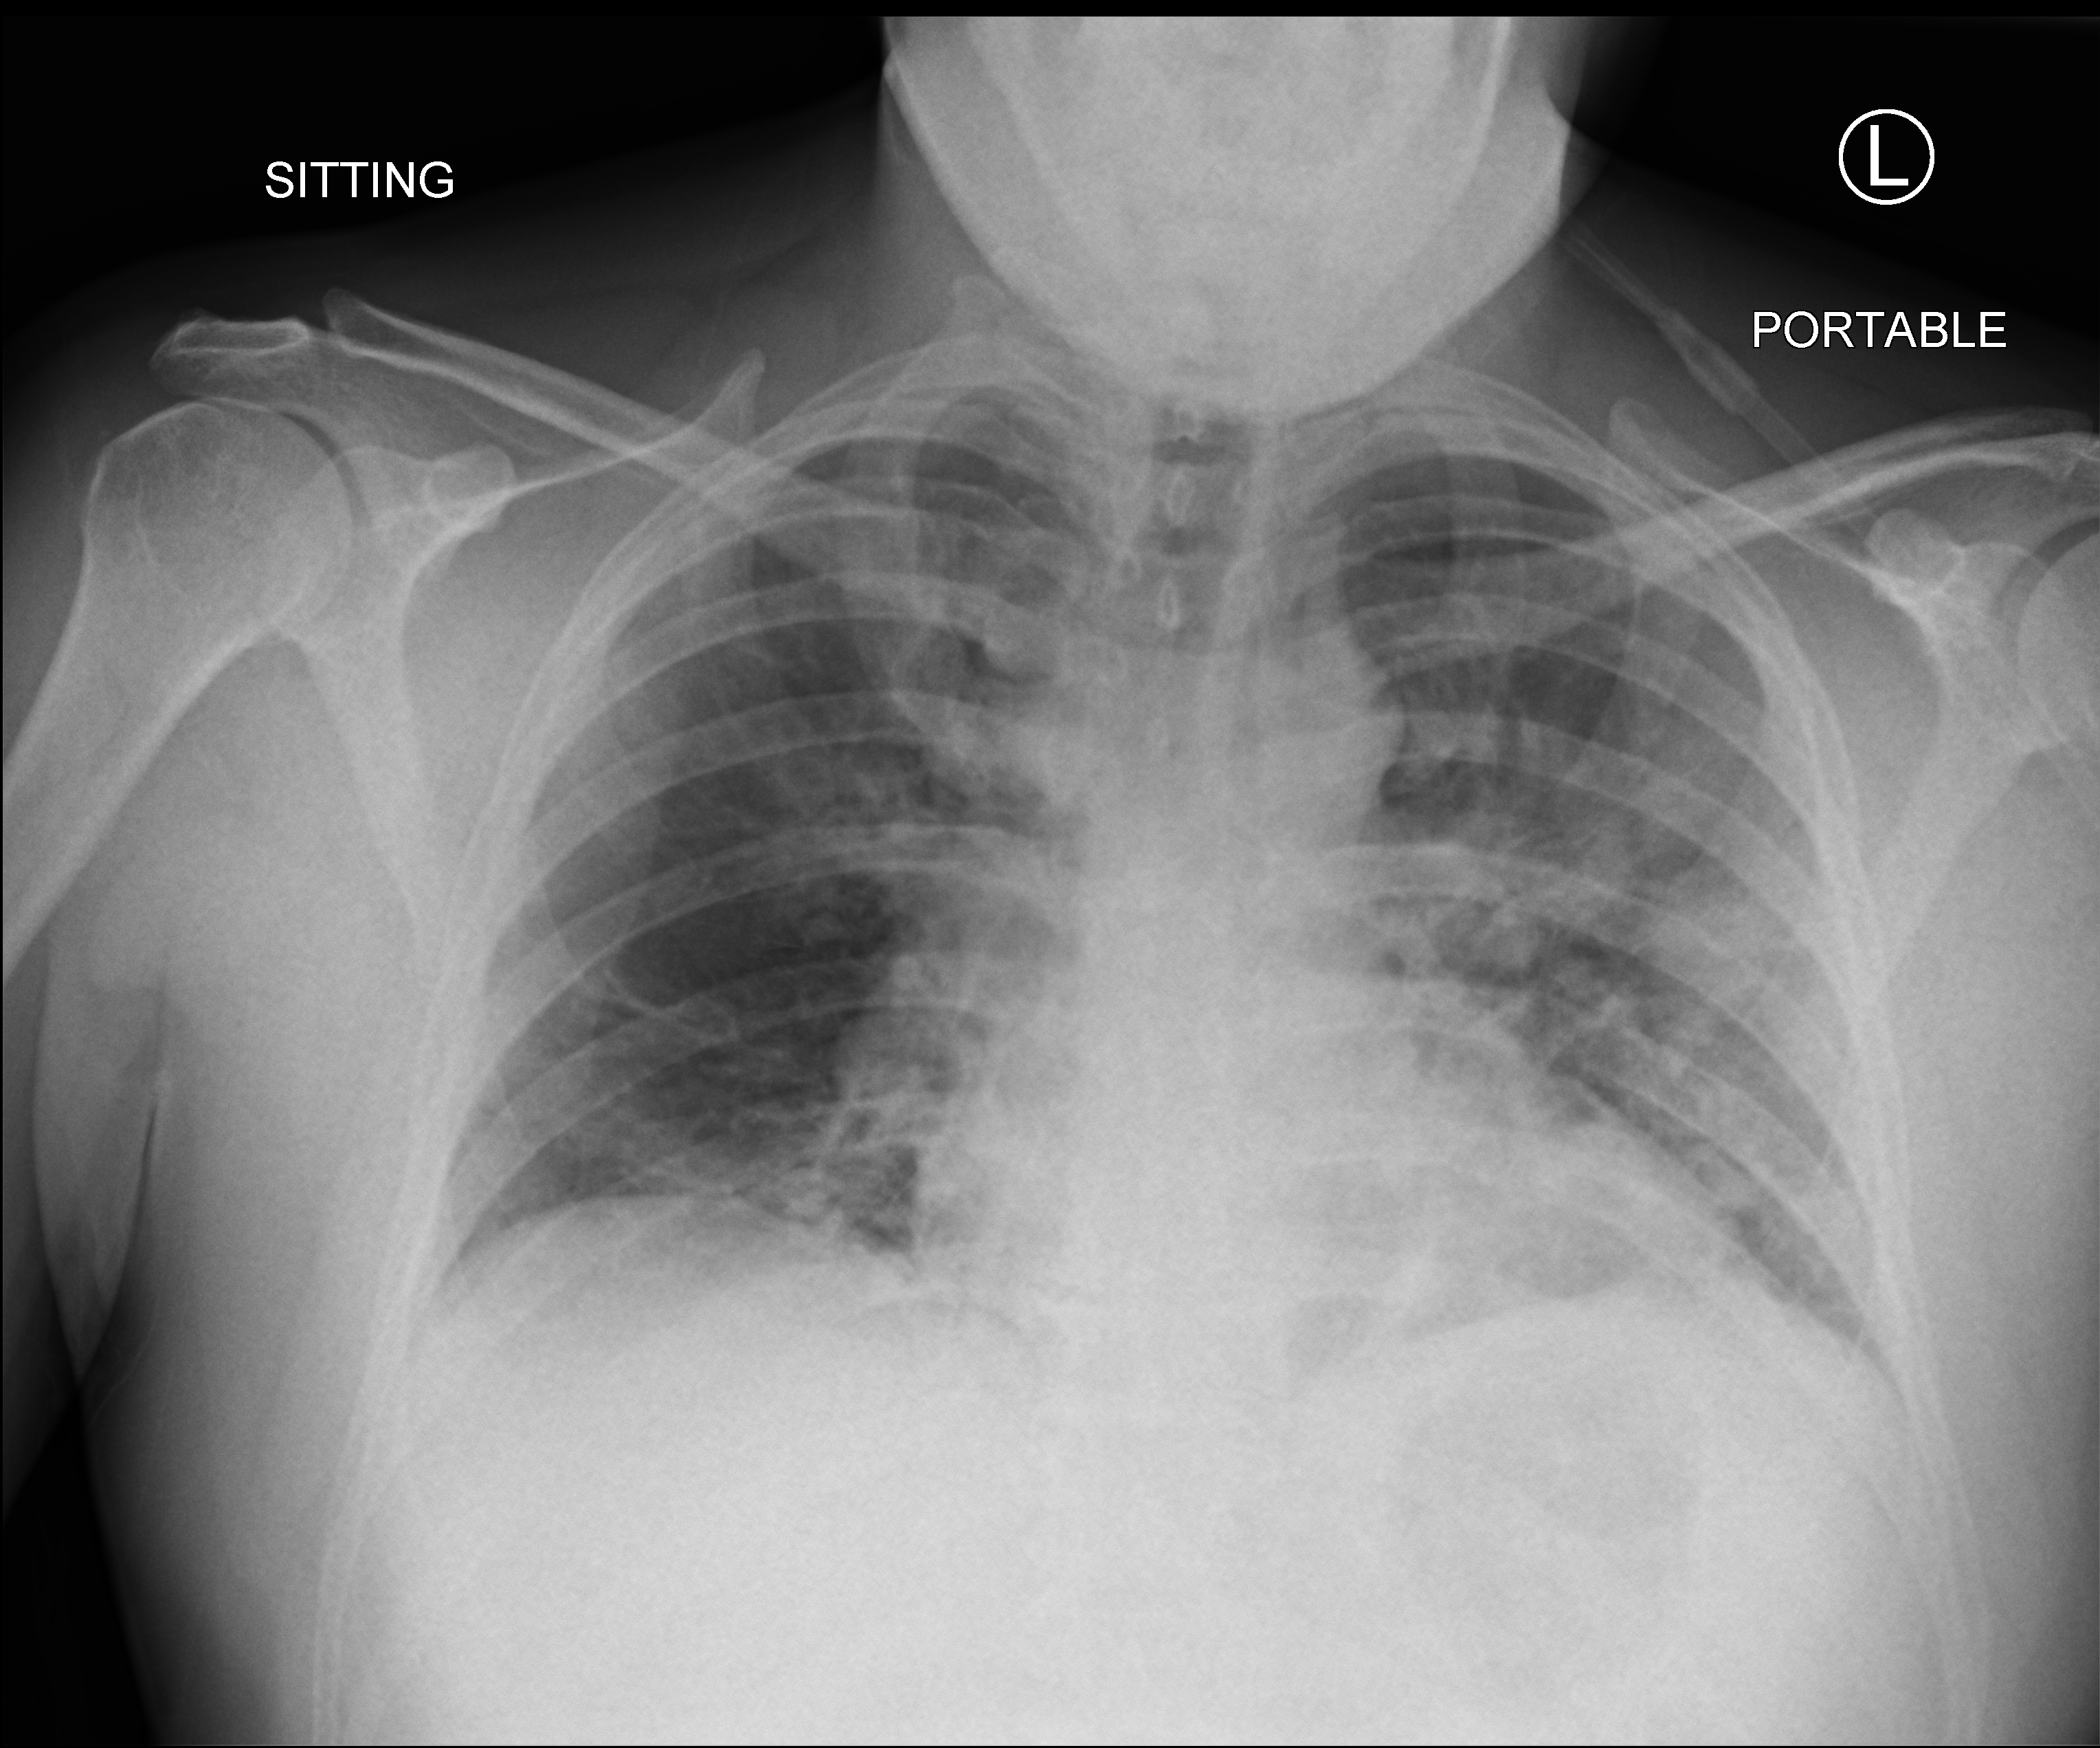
Frontal chest film.
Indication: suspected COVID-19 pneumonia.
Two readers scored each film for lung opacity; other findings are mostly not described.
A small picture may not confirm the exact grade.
Right lung: ground-glass opacity, involving under 25%. Left lung: mixed opacity, mostly ground-glass, involving 25–75% (readers differ).